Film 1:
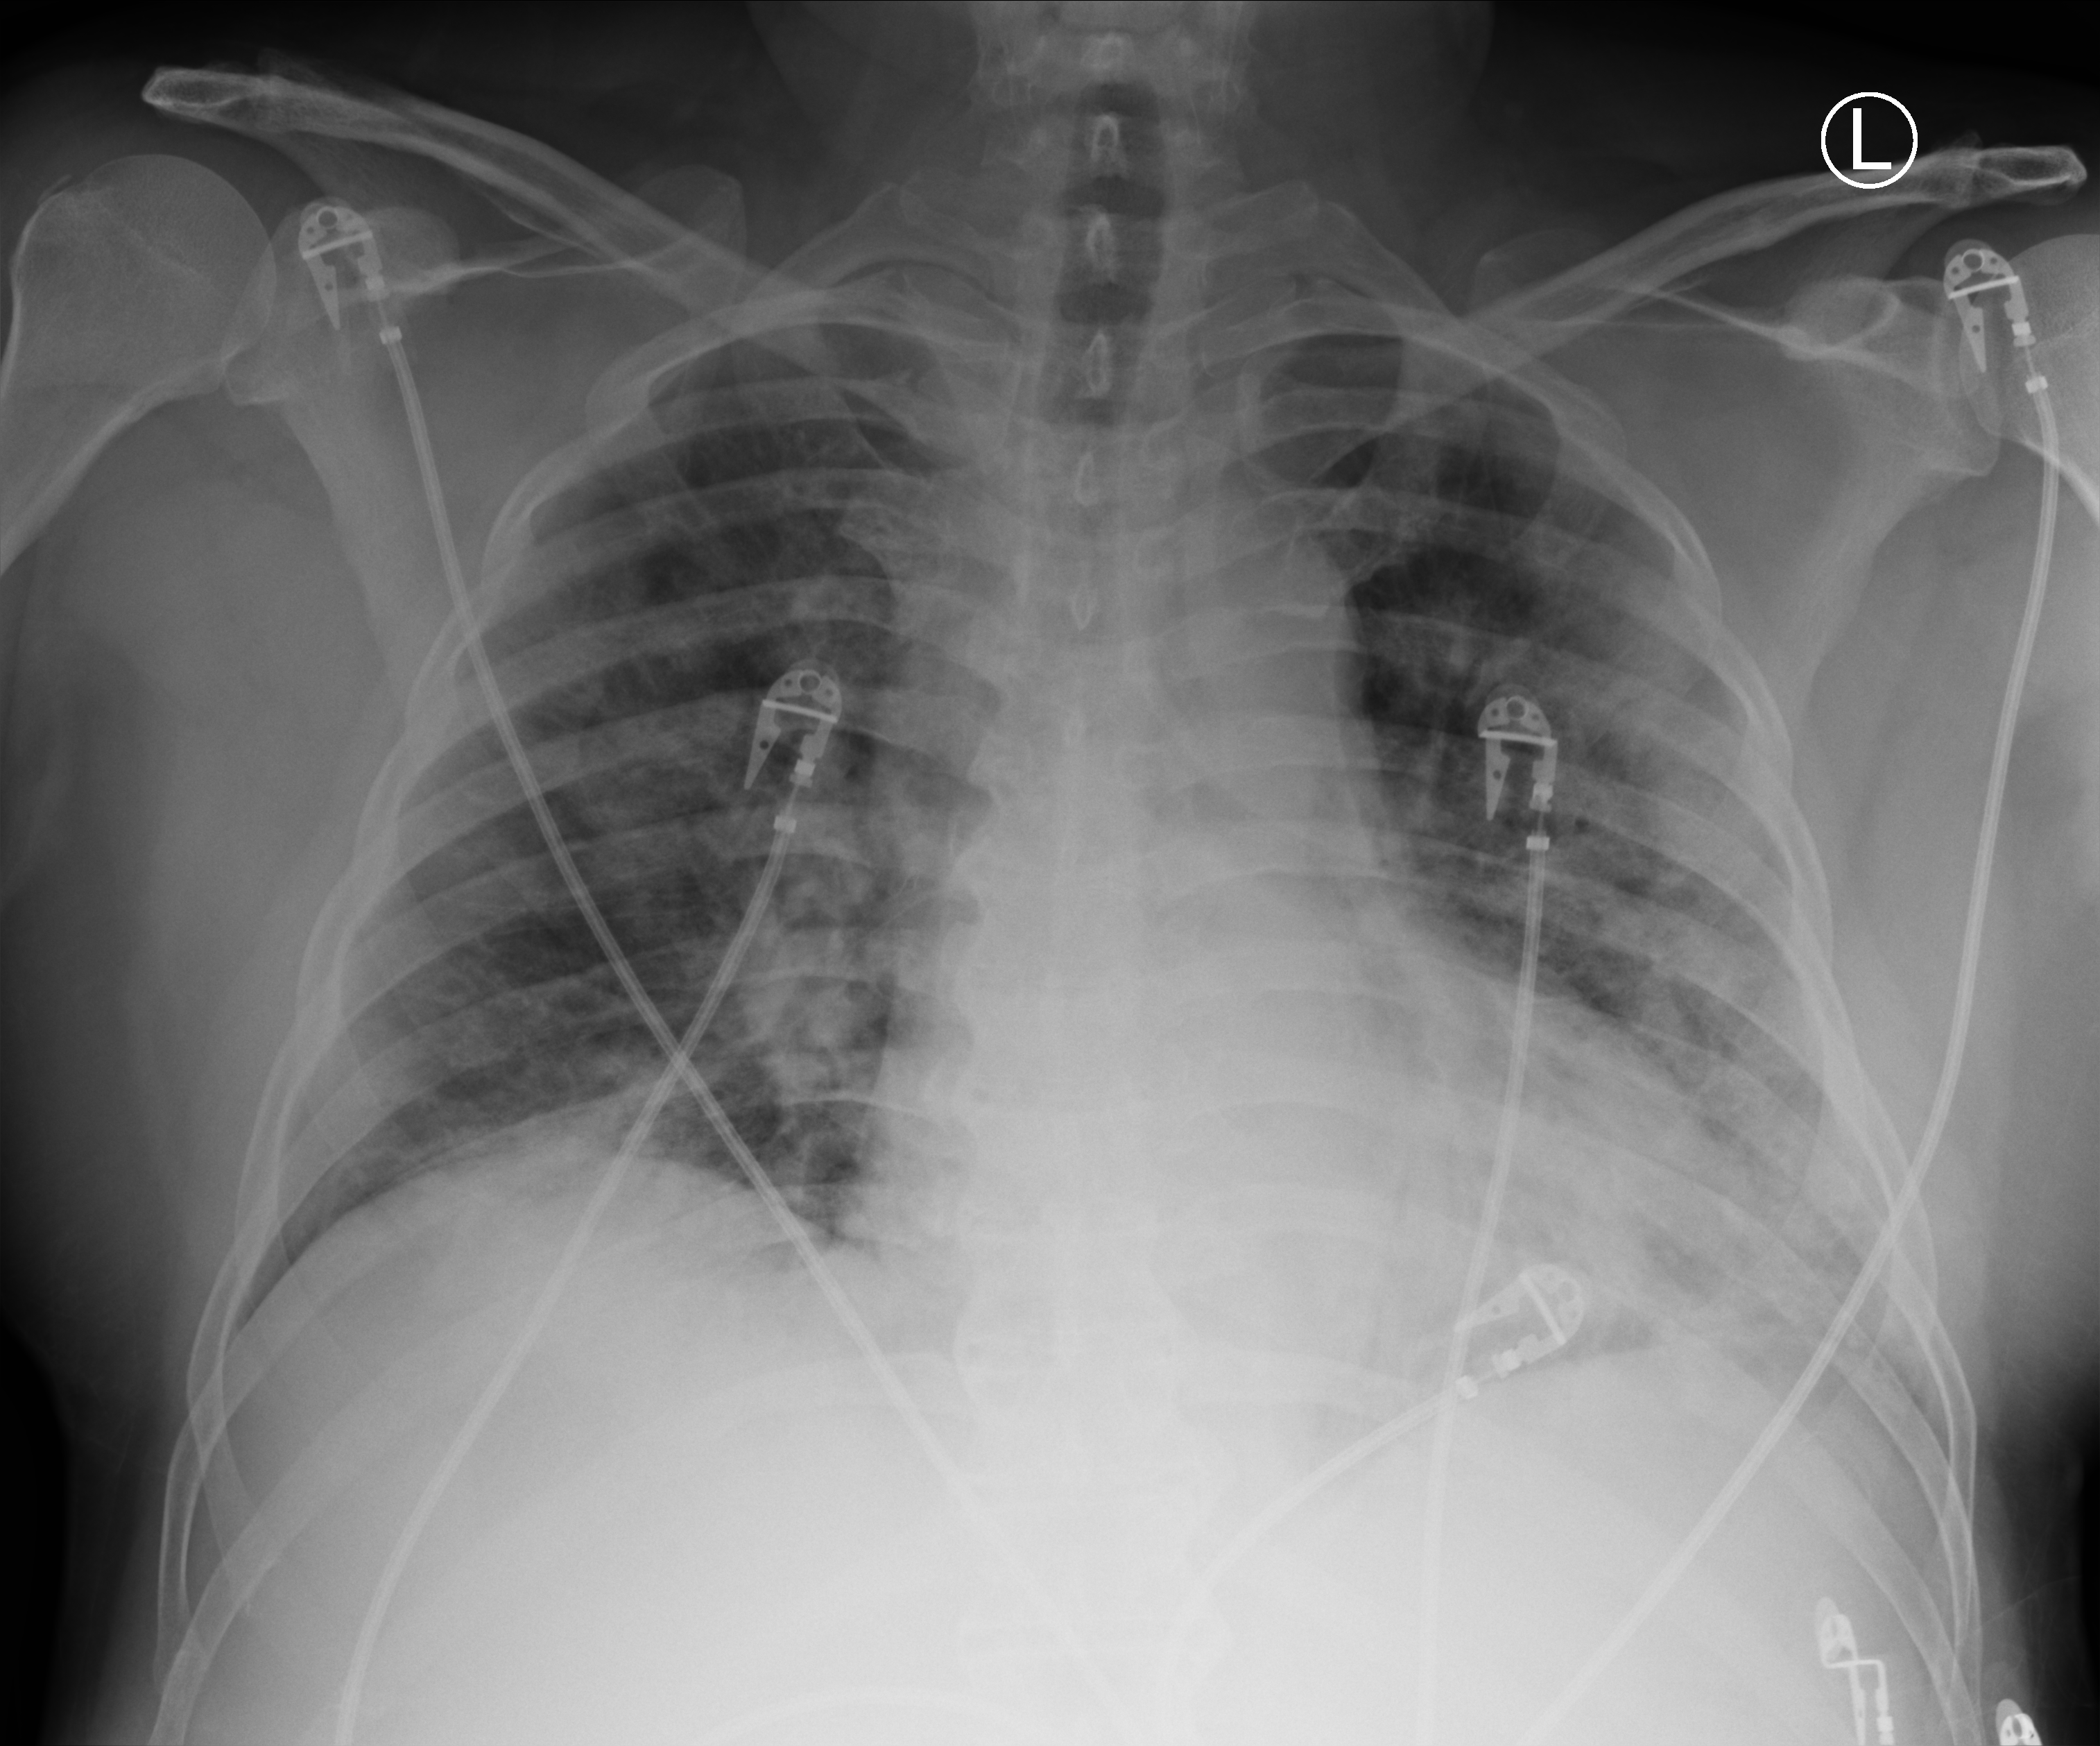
Frontal chest film.
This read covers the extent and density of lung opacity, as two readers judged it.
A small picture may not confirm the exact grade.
Right lung: mixed opacity, mostly ground-glass, involving 51–100% (readers differ). Left lung: mixed opacity, mostly consolidation, involving 51–100% (readers differ).
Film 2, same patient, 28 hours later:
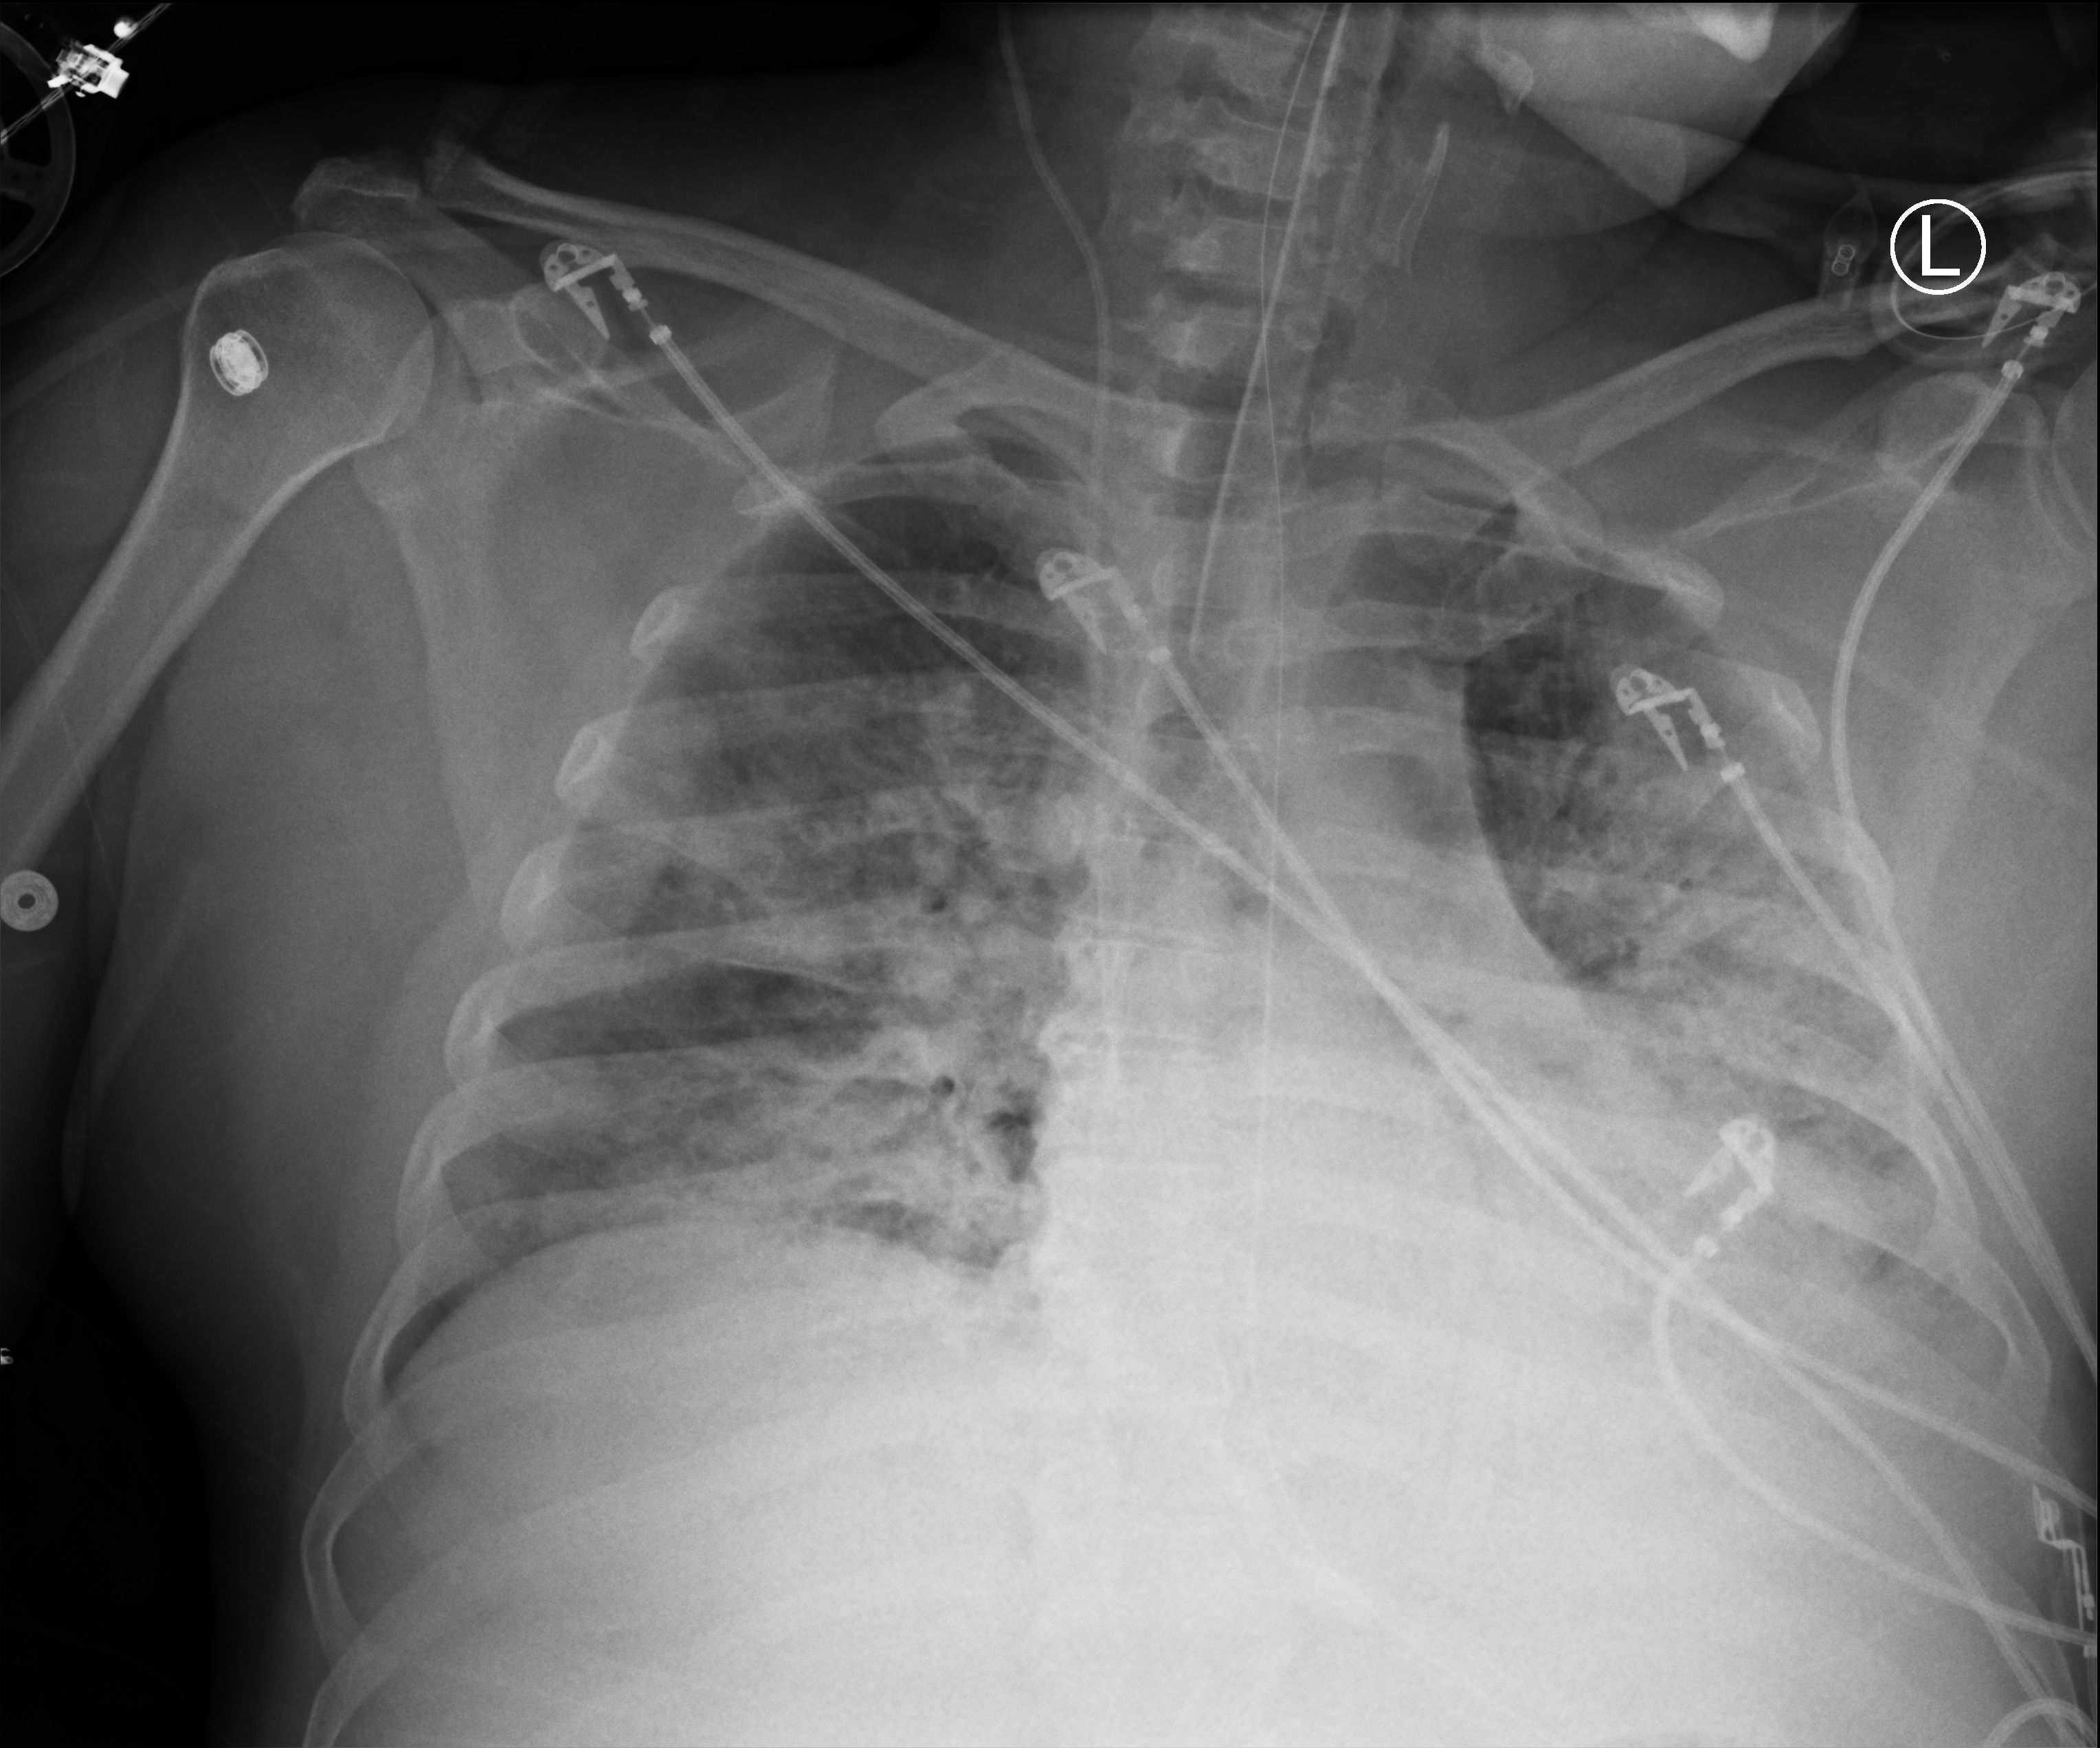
Right lung: mixed opacity, mostly consolidation, involving 51–100% (readers differ). Left lung: one reader saw the densest grade of opacity (grade 4, white-out), involving over 75%; the other saw mixed opacity, mostly consolidation, involving 51–75%.
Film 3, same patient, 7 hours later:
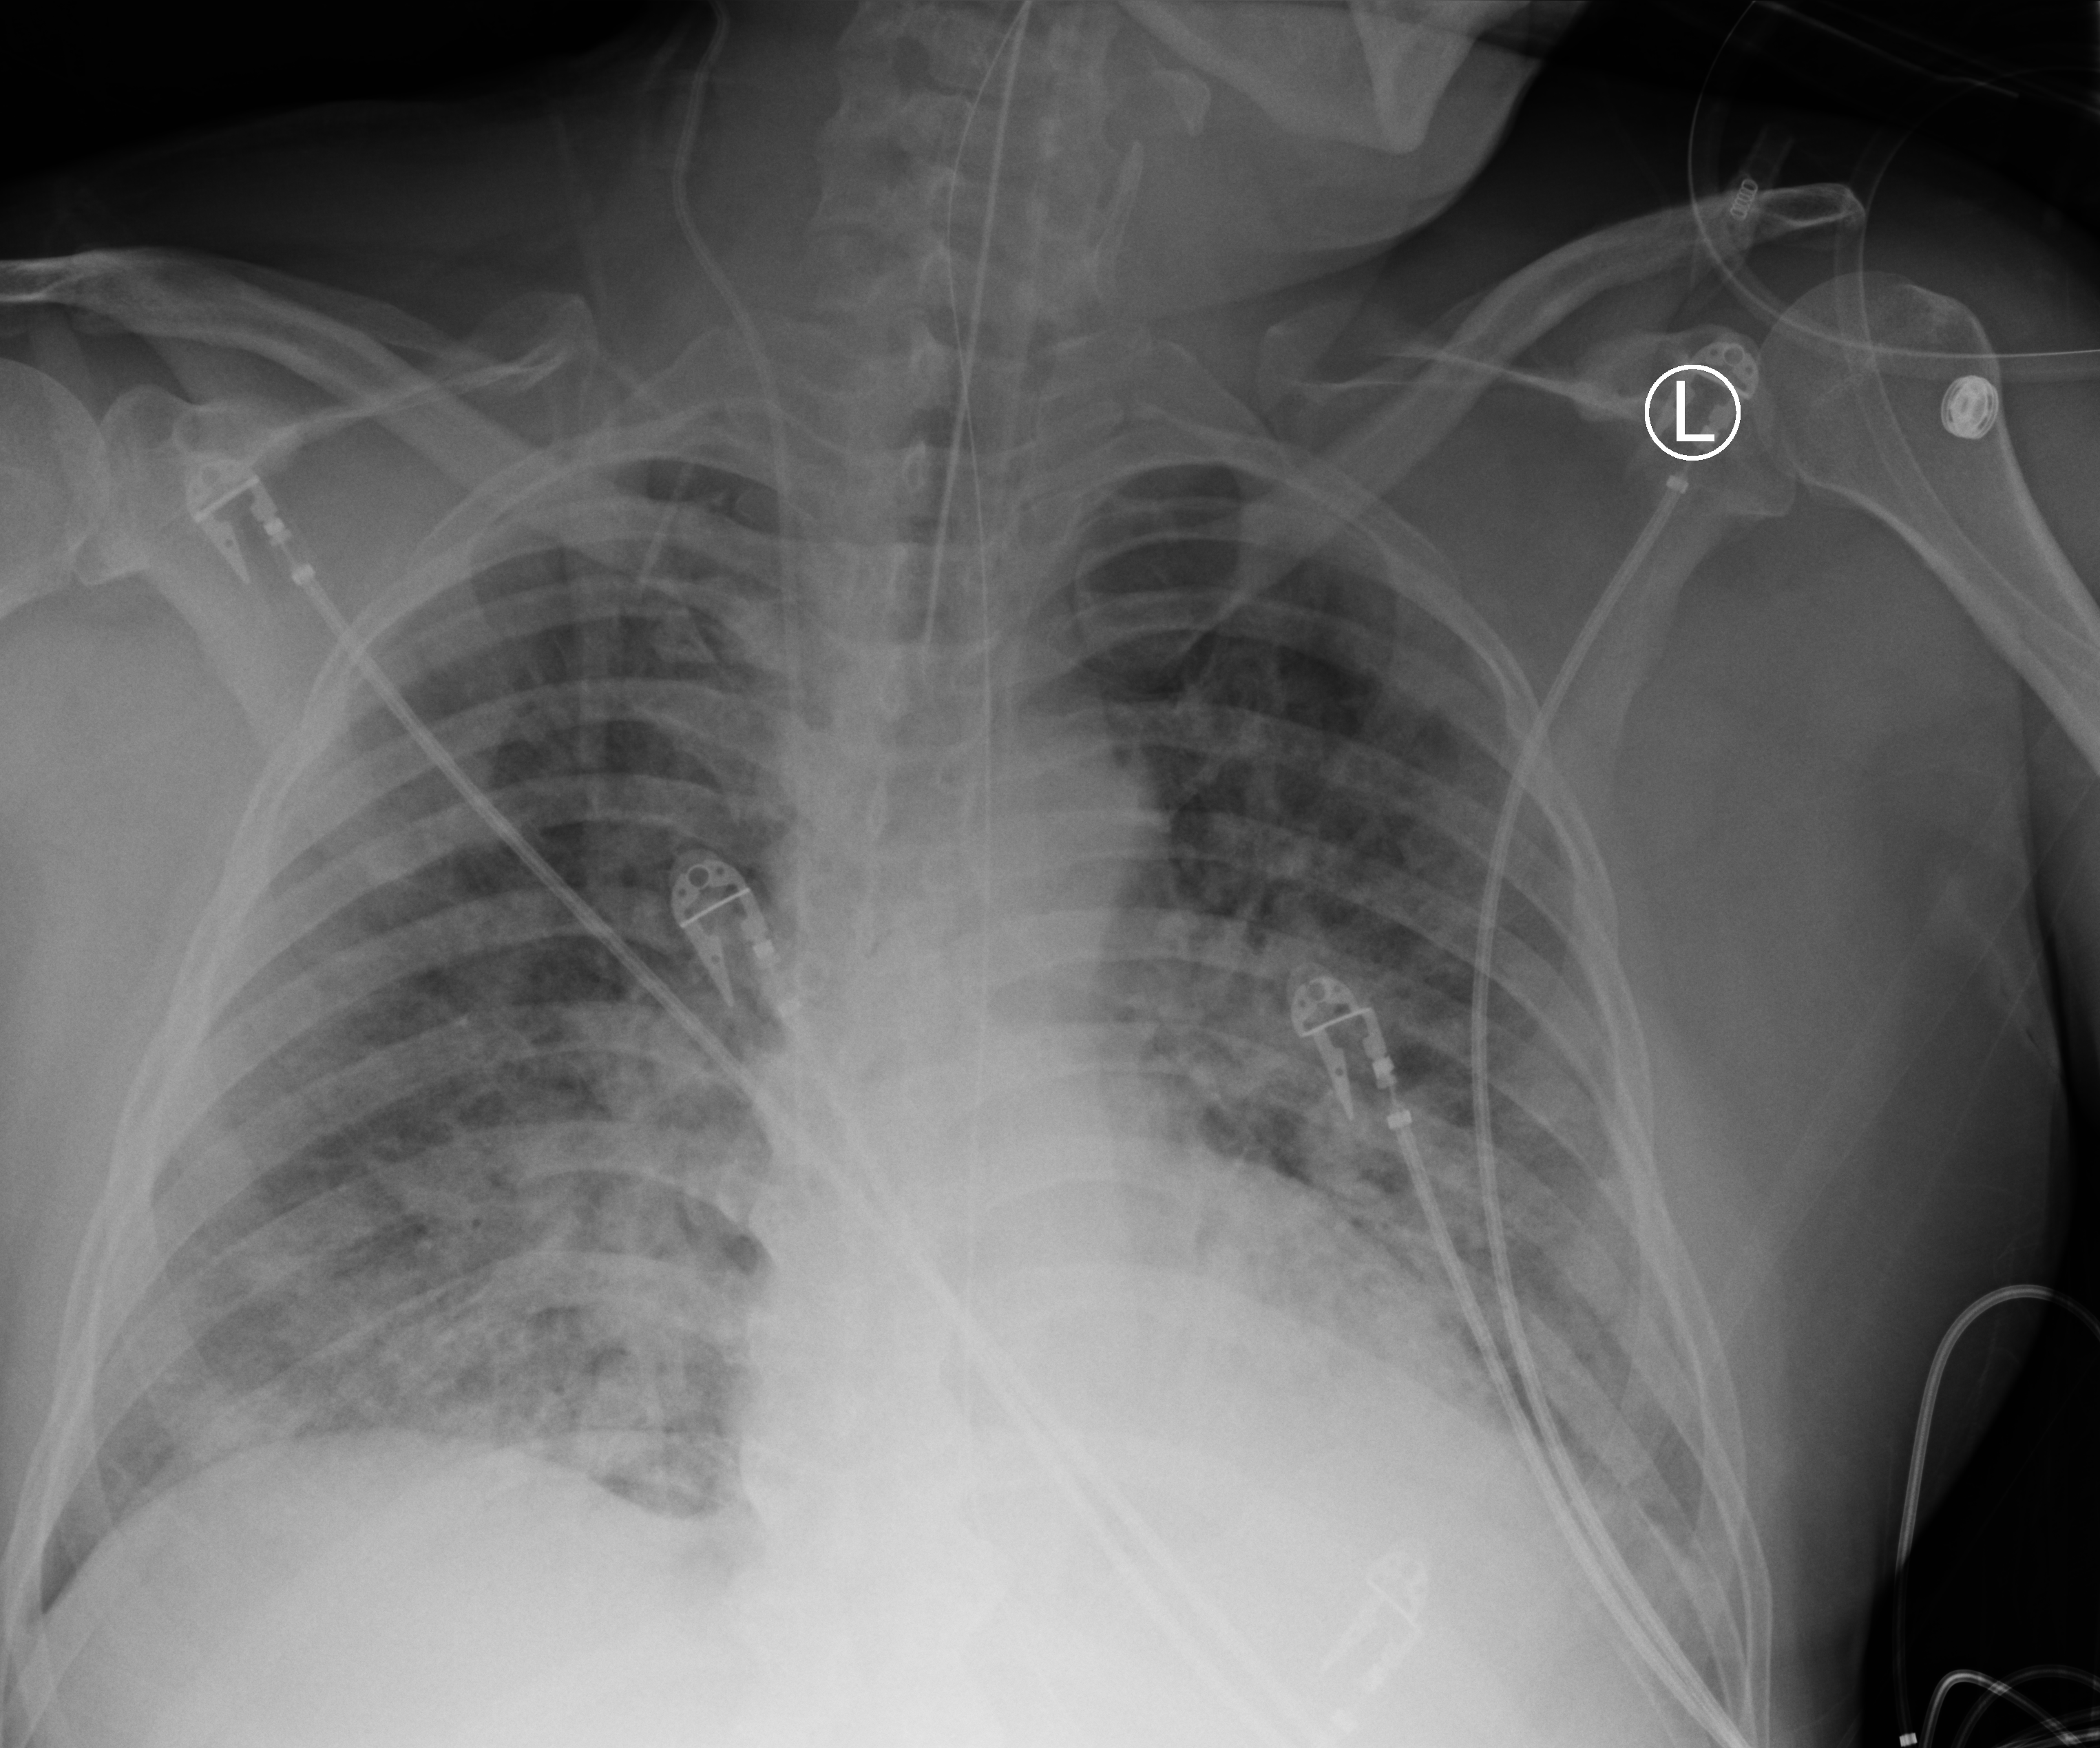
Right lung: one reader saw mixed opacity, mostly ground-glass, involving over 75%; the other saw mixed opacity, mostly consolidation, involving 51–75%. Left lung: one reader saw mixed opacity, mostly ground-glass, involving over 75%; the other saw mixed opacity, mostly consolidation, involving 51–75%.
The first and last films have the same mean total extent, 7 of 8.